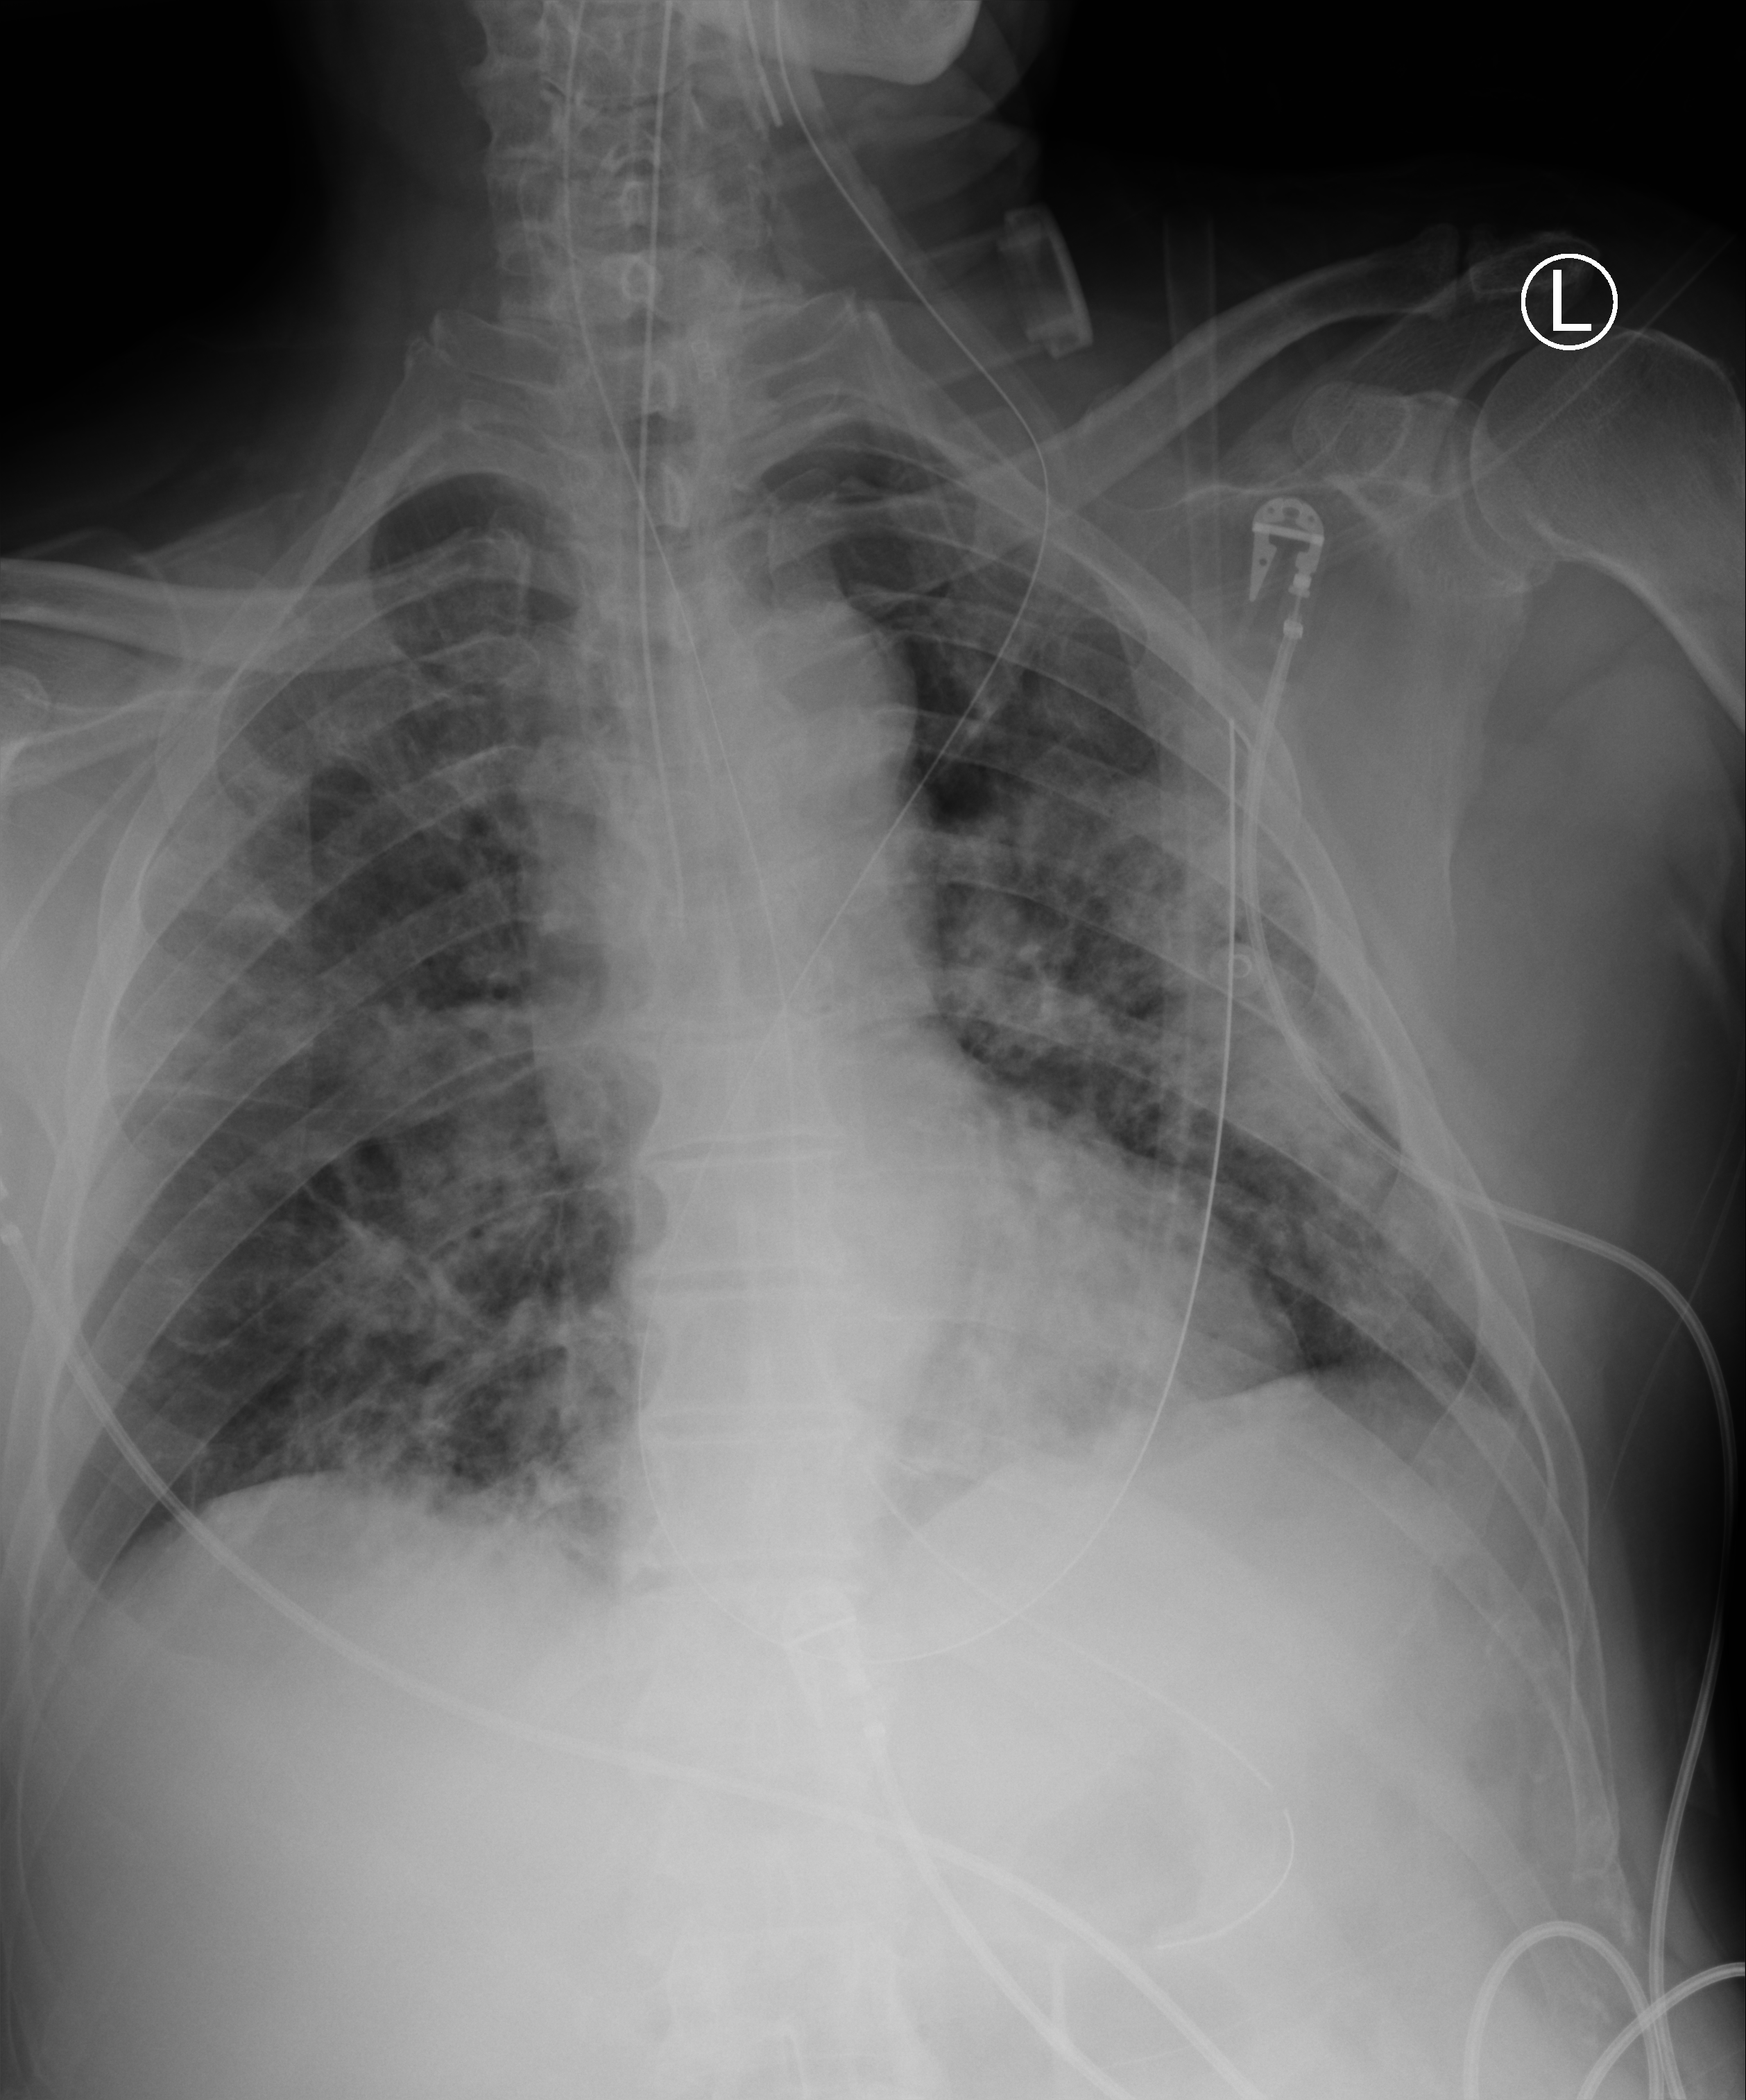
Frontal chest film.
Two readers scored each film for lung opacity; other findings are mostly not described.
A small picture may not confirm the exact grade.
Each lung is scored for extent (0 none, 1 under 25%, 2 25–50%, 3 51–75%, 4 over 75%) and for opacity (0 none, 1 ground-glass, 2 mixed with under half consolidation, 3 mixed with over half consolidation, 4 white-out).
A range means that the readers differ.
Right lung extent 3, opacity 2–3; left lung extent 3–4, opacity 3. Mean totals: extent 6.5 of 8, opacity 5.5 of 8.